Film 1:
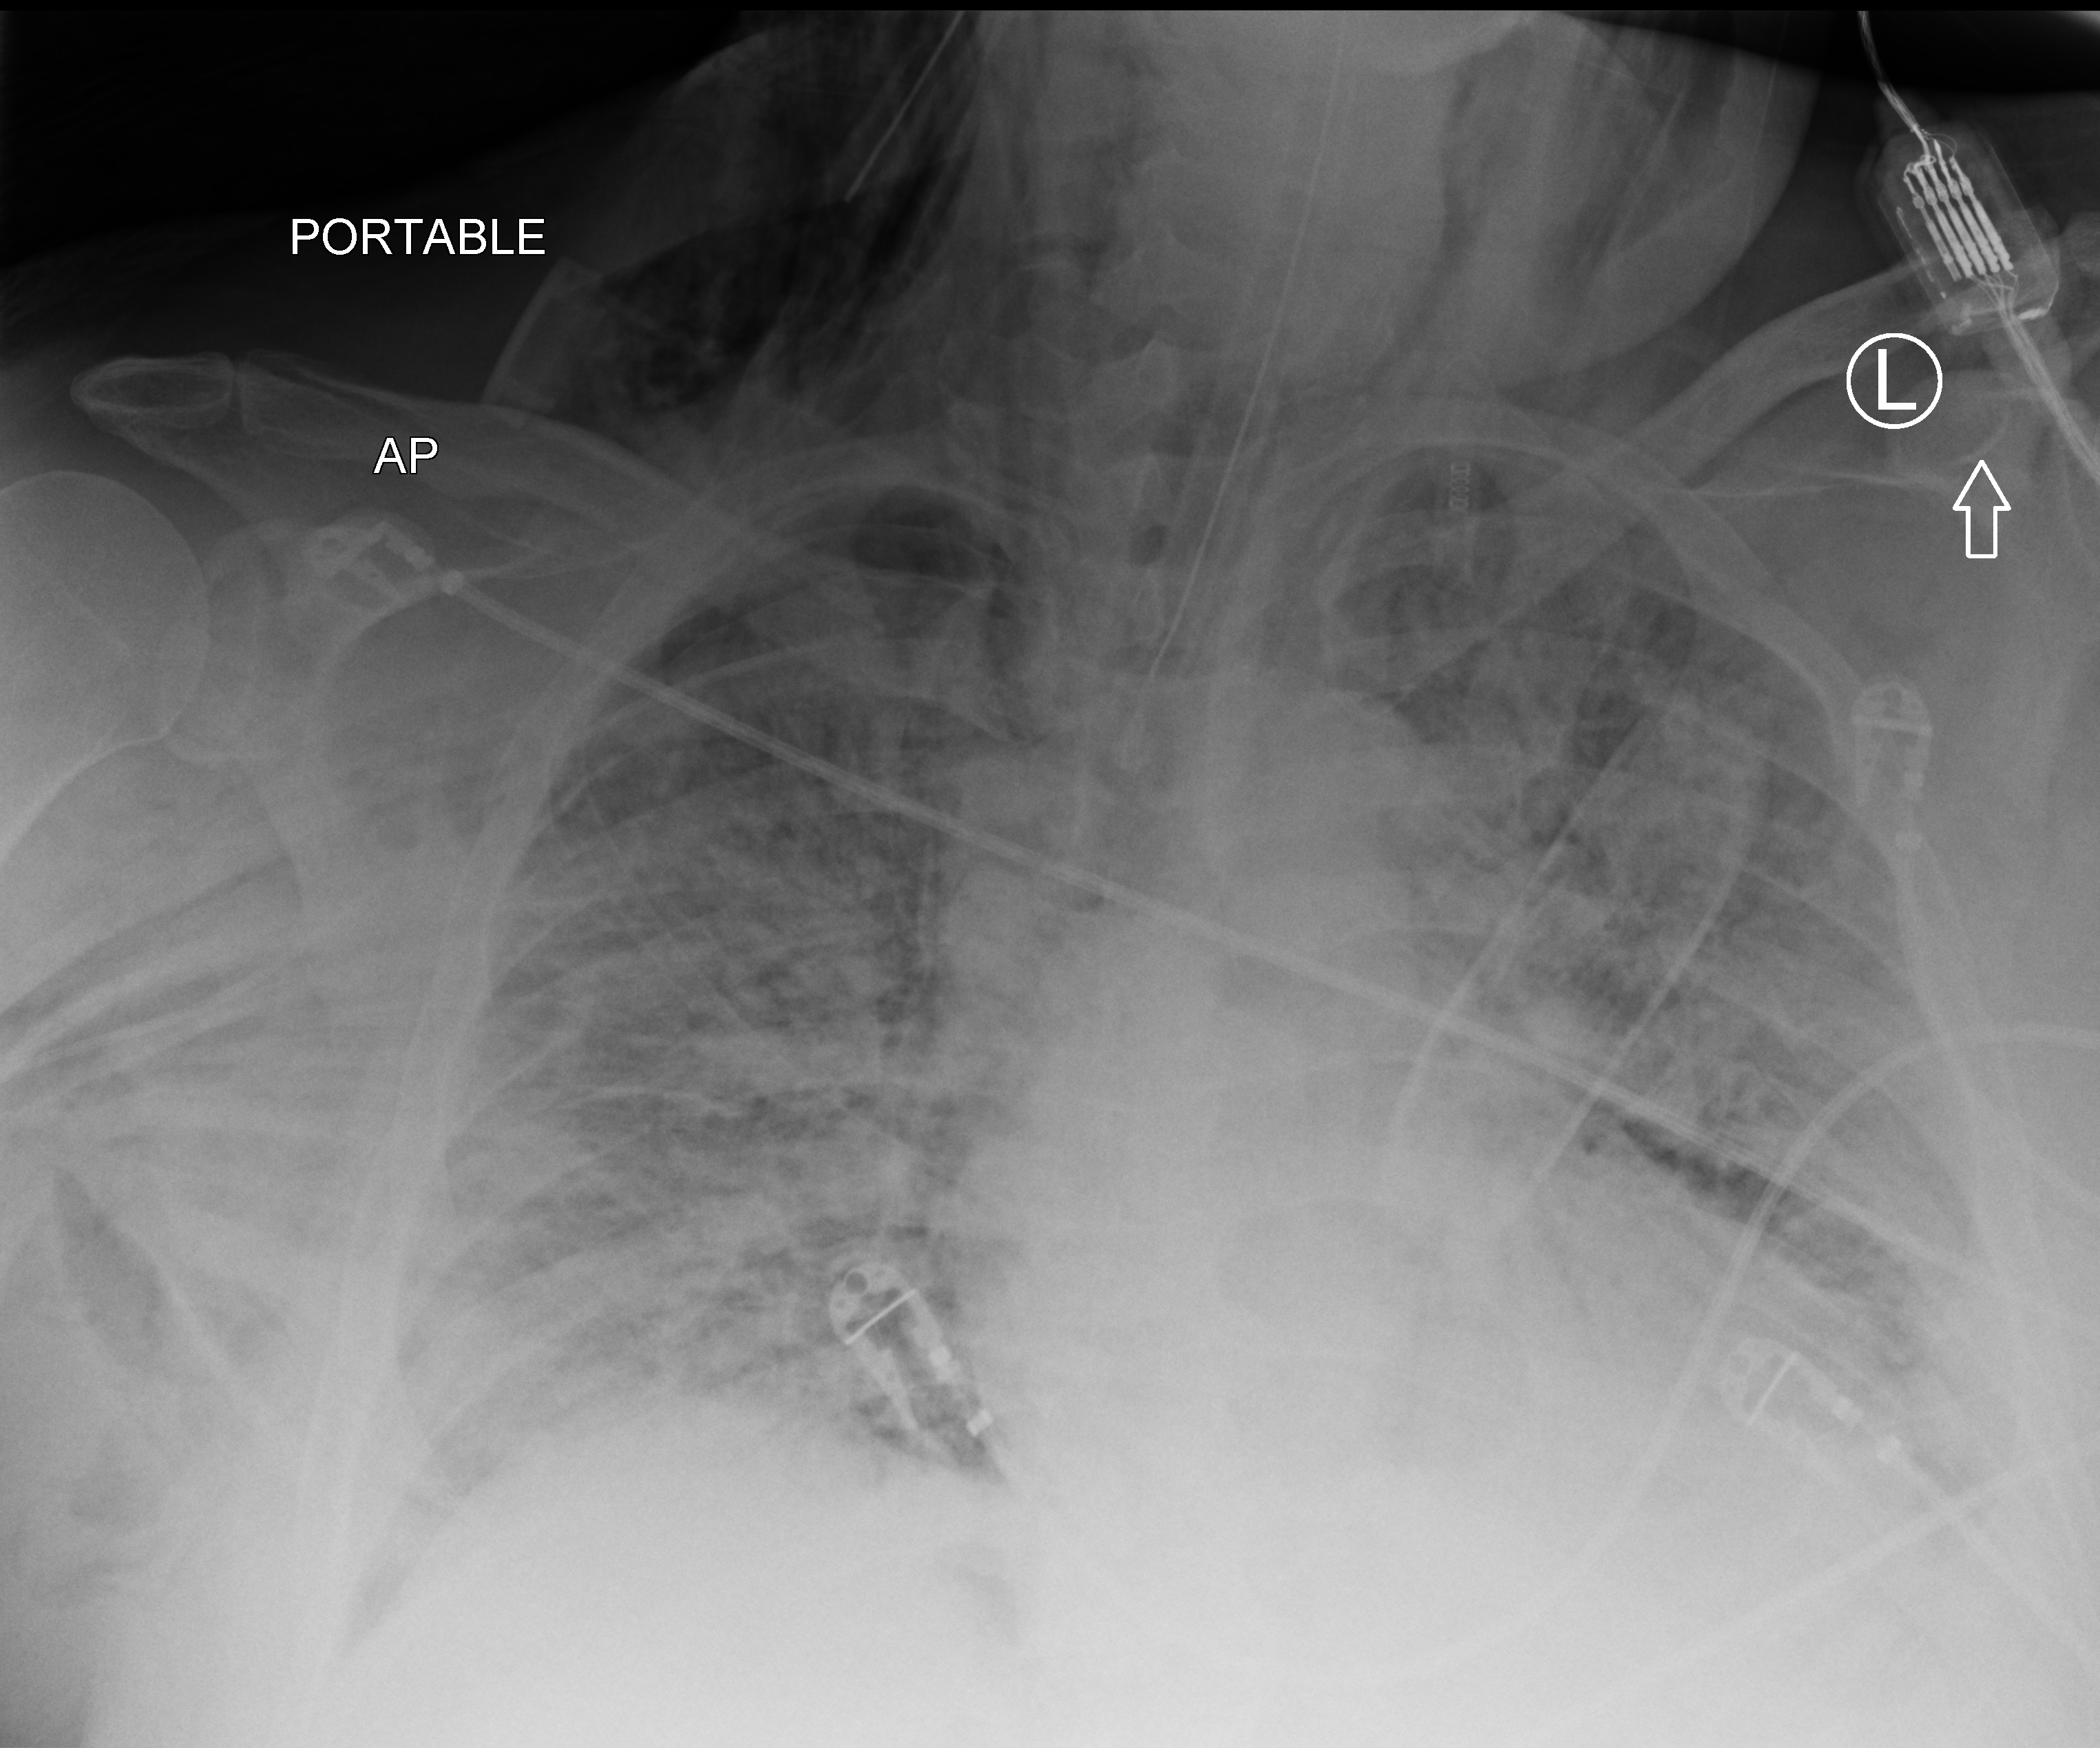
Chest X-ray, frontal view.
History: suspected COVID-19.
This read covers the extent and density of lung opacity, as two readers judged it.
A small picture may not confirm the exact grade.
Right lung: the densest grade of opacity (grade 4, white-out), involving over 75%. Left lung: the densest grade of opacity (grade 4, white-out), involving over 75%.
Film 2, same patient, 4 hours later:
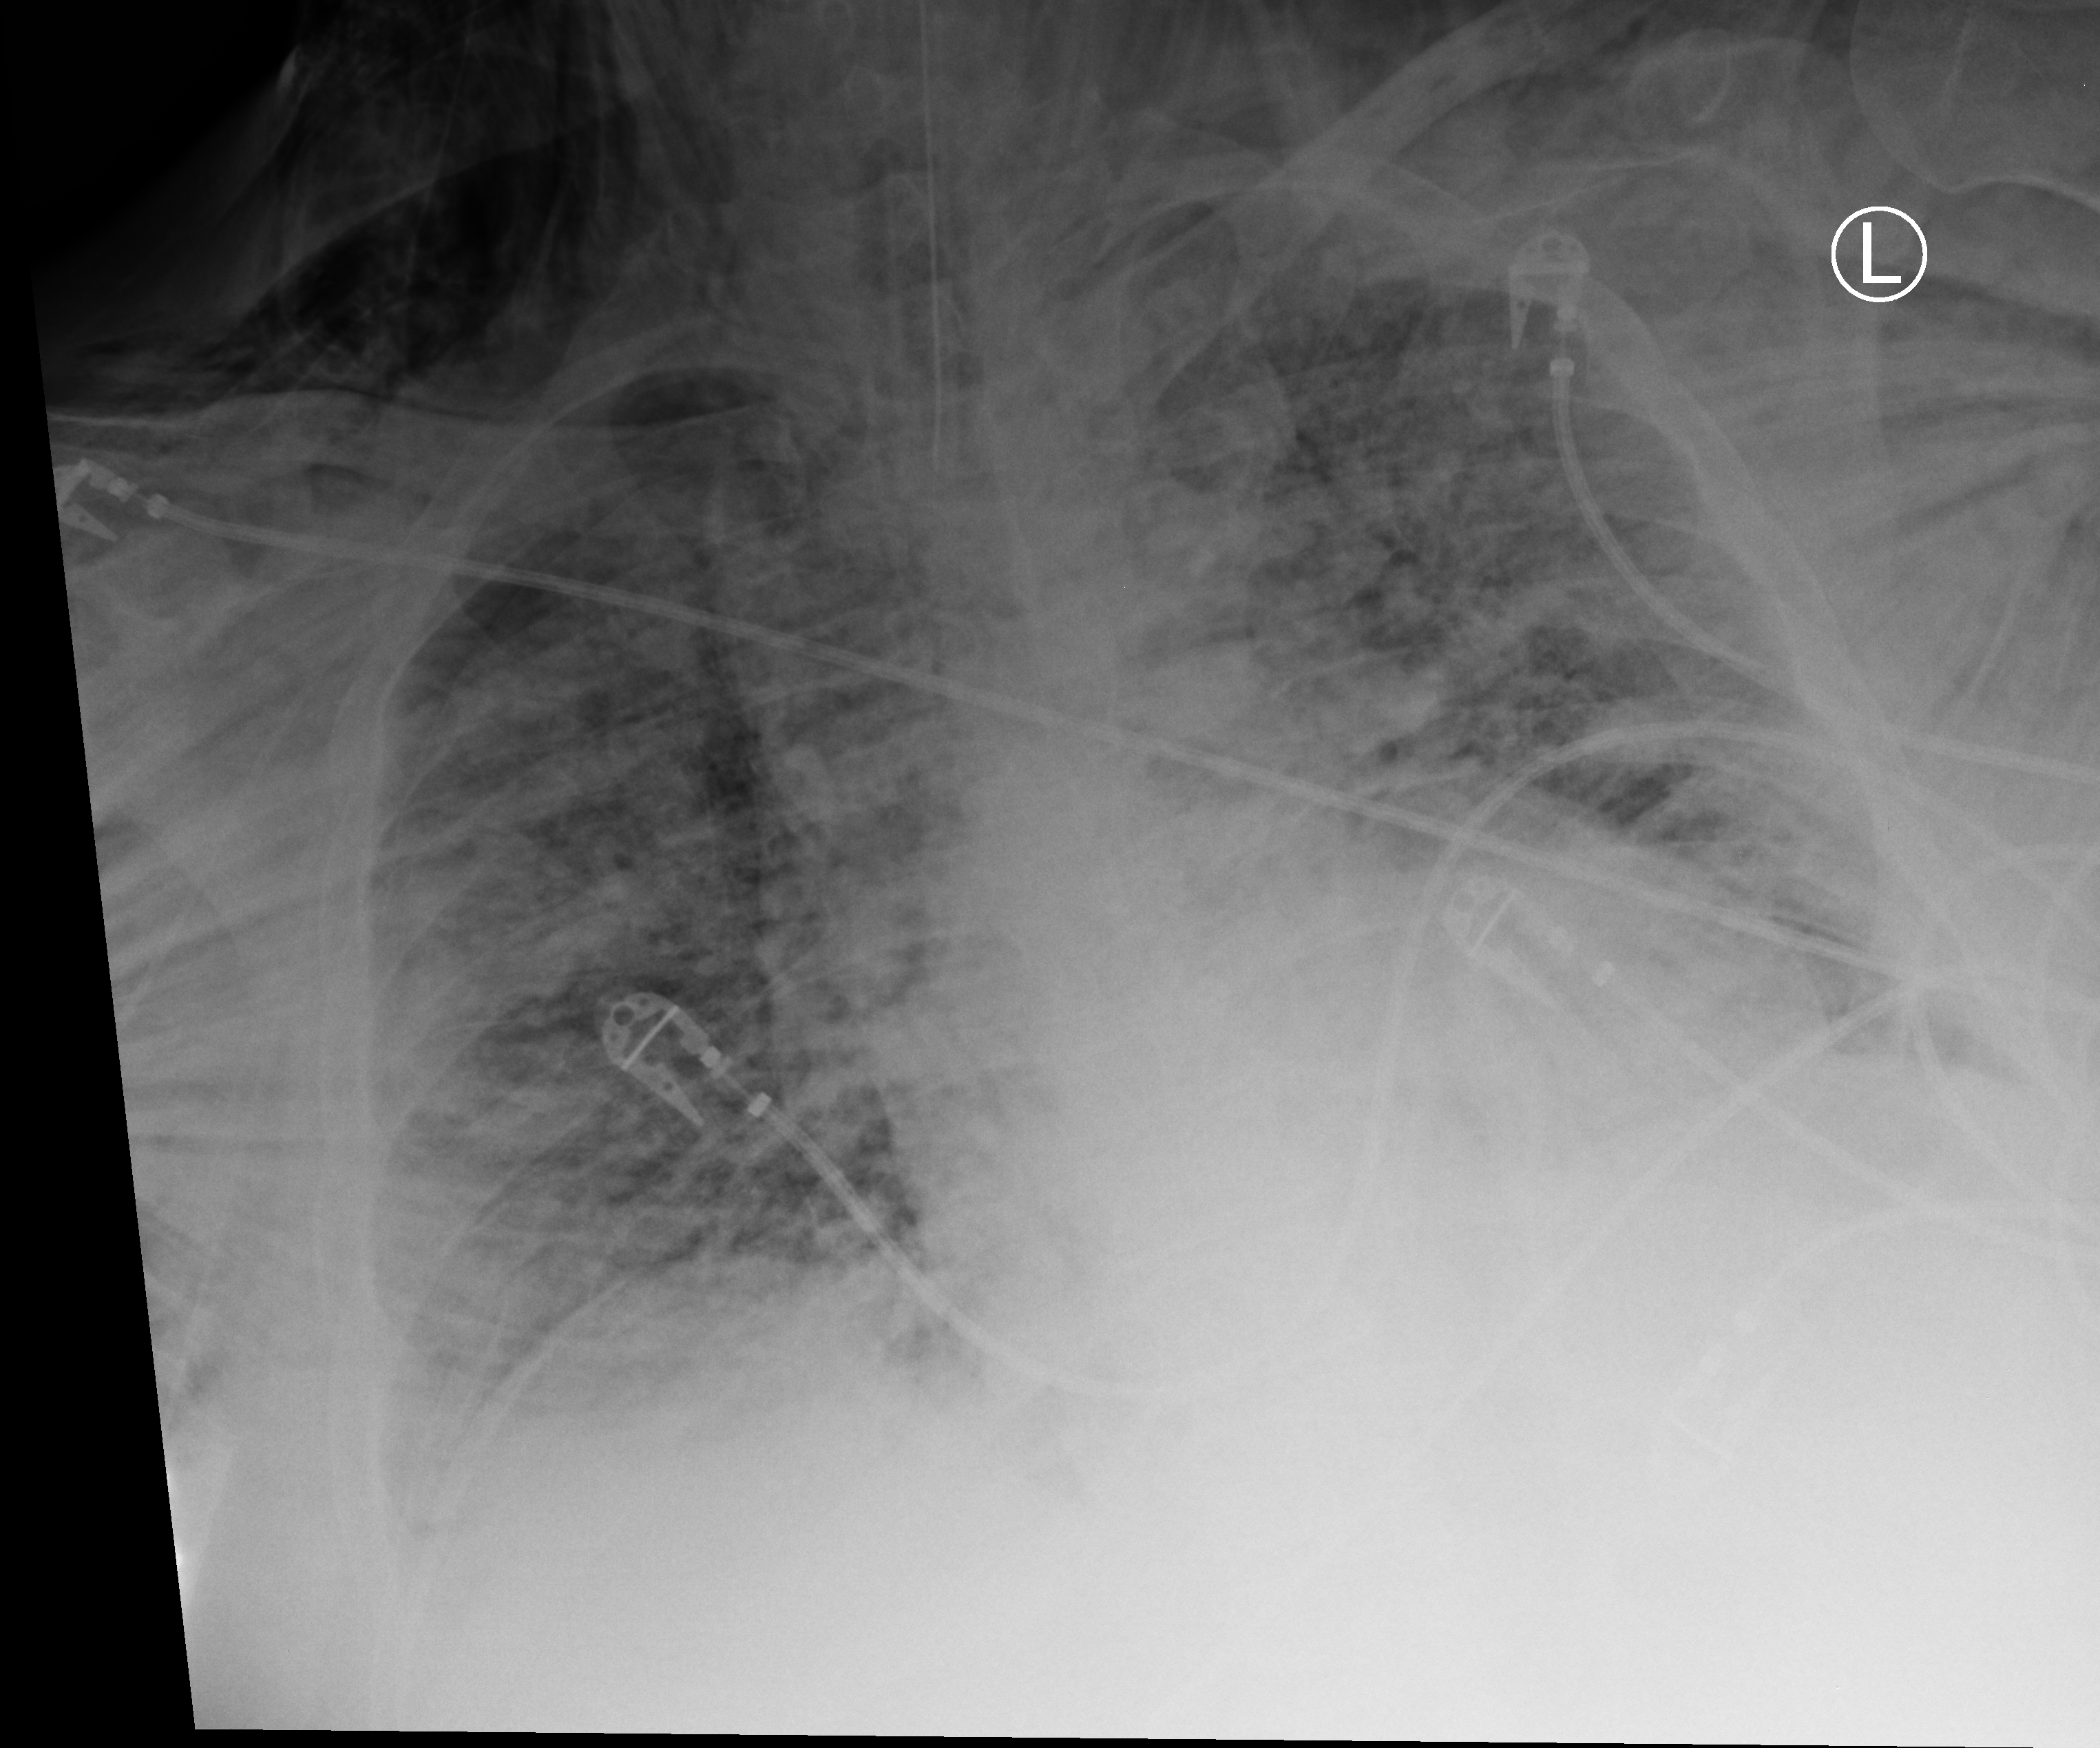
Right lung: the densest grade of opacity (grade 4, white-out), involving over 75%. Left lung: the densest grade of opacity (grade 4, white-out), involving over 75%.
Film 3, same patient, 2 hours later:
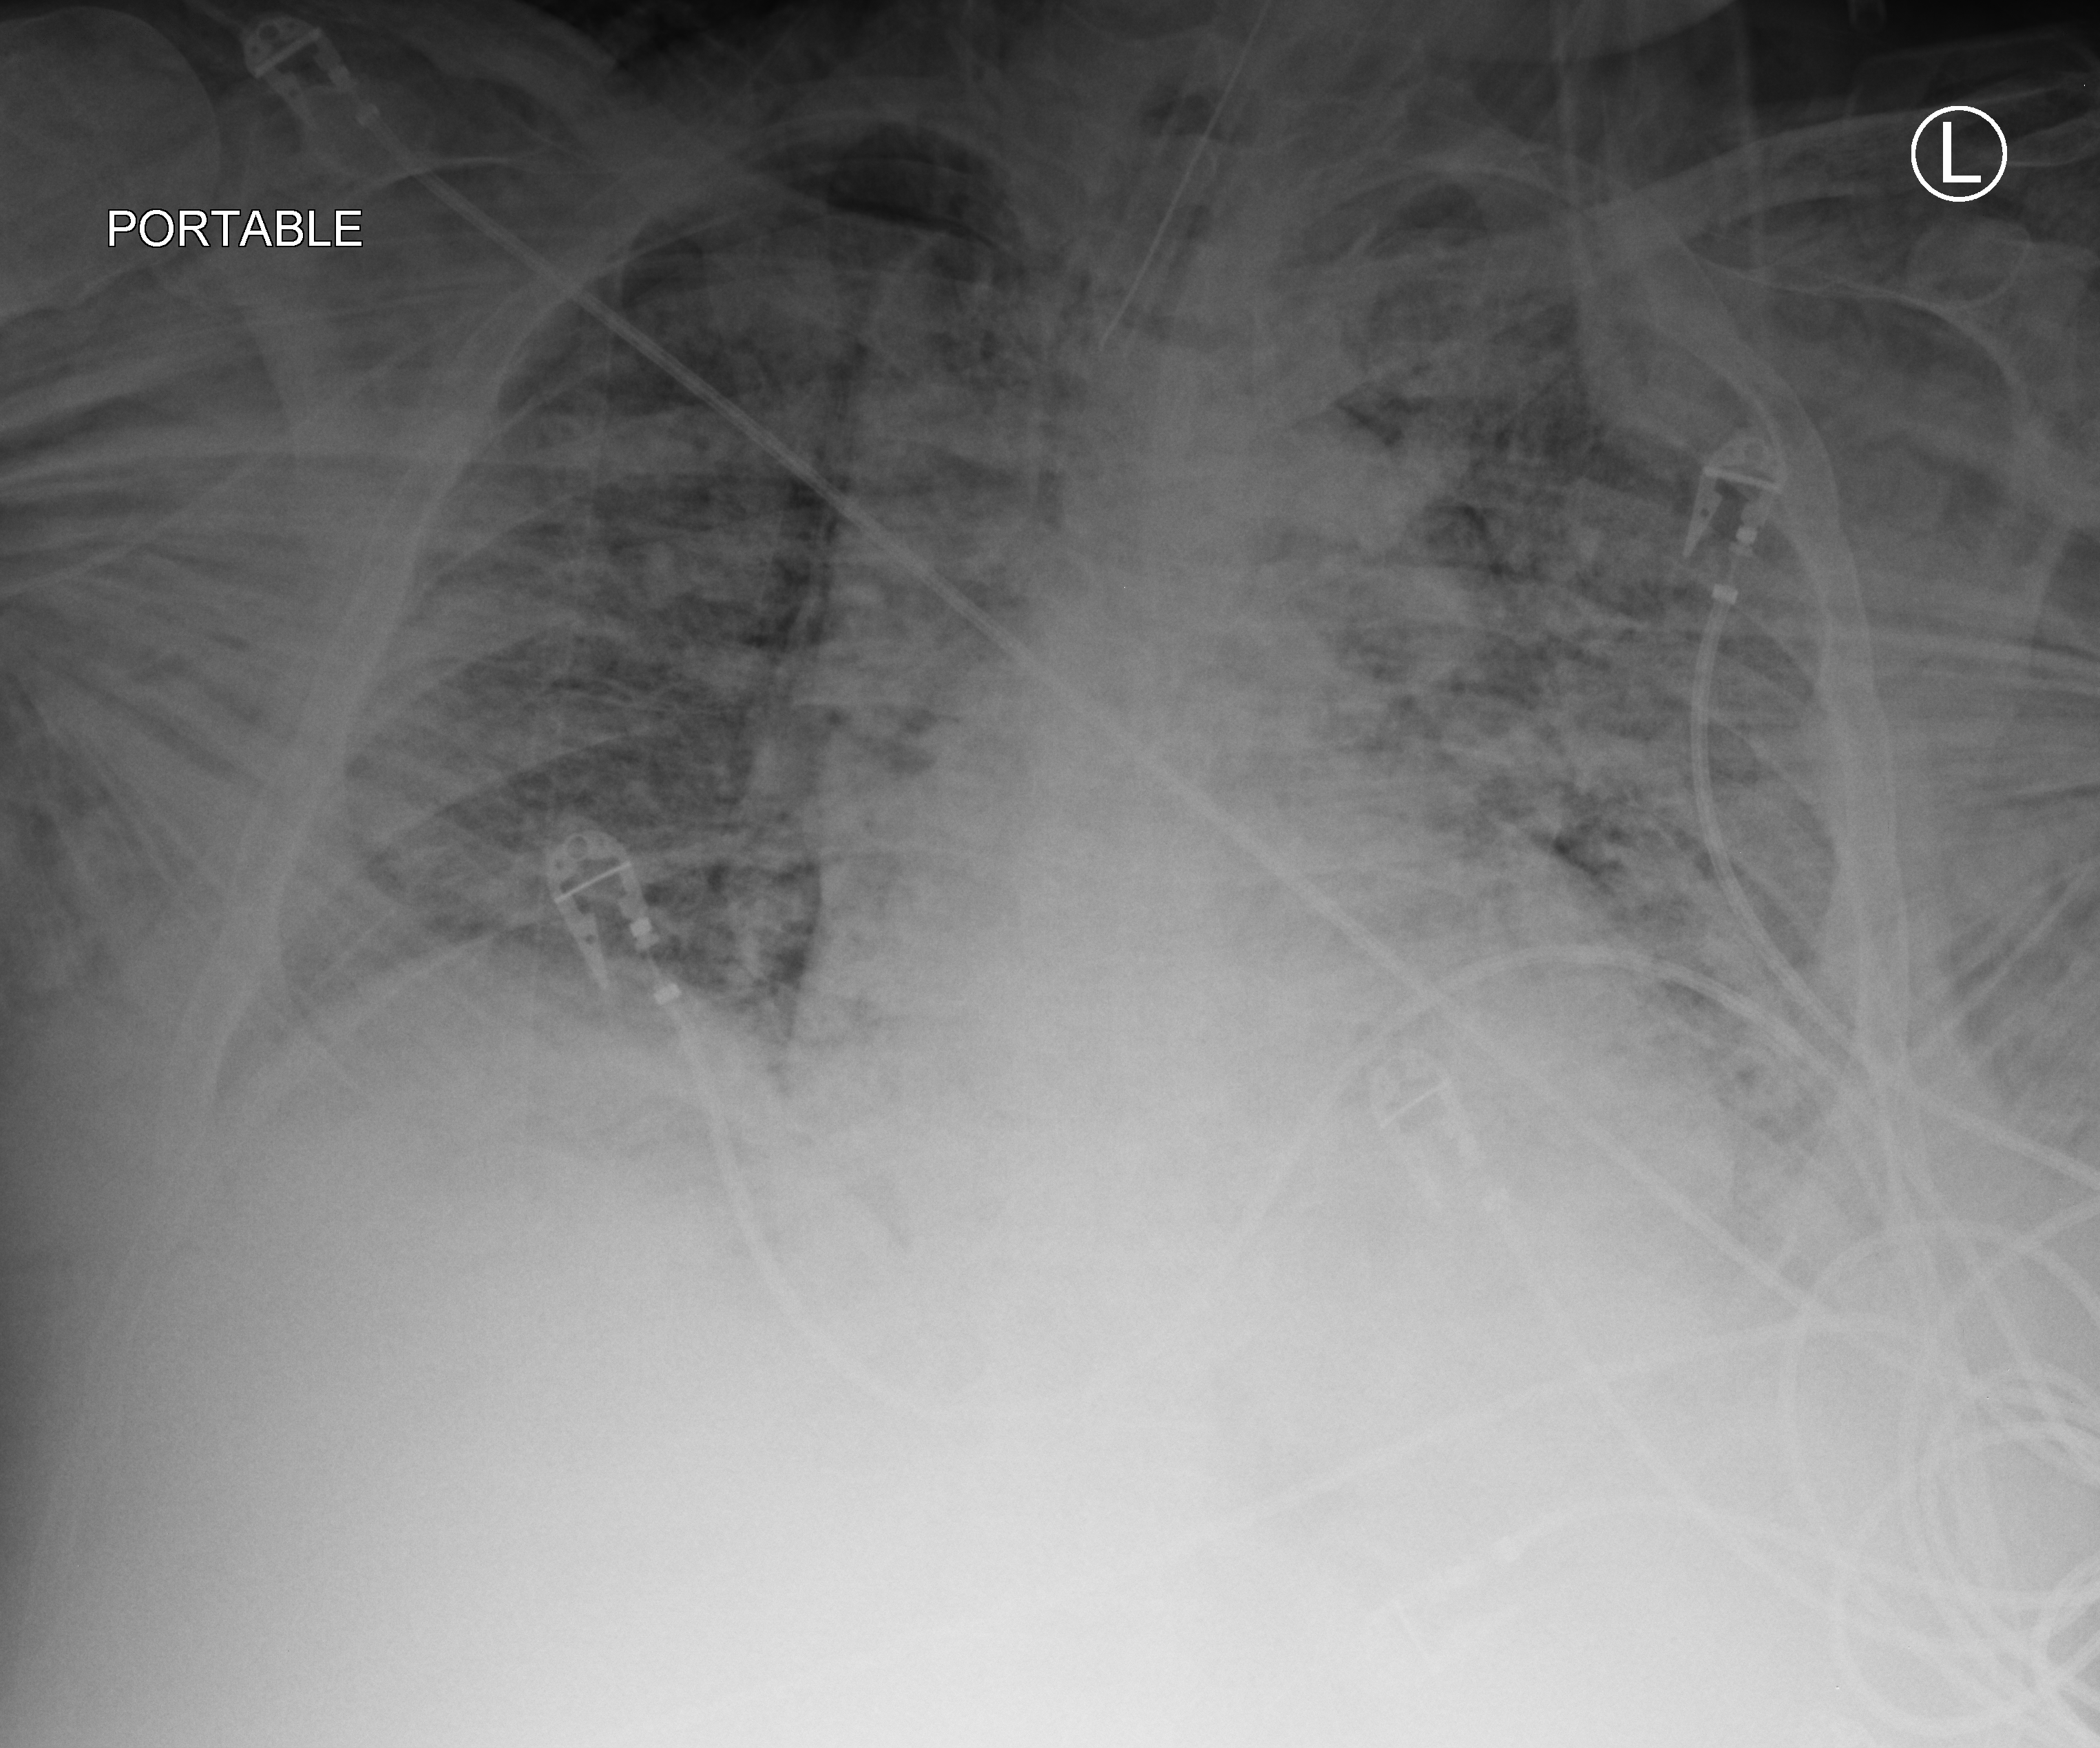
Right lung: the densest grade of opacity (grade 4, white-out), involving over 75%. Left lung: the densest grade of opacity (grade 4, white-out), involving over 75%.
Mean total extent is 8 of 8 on both the first and the last film.